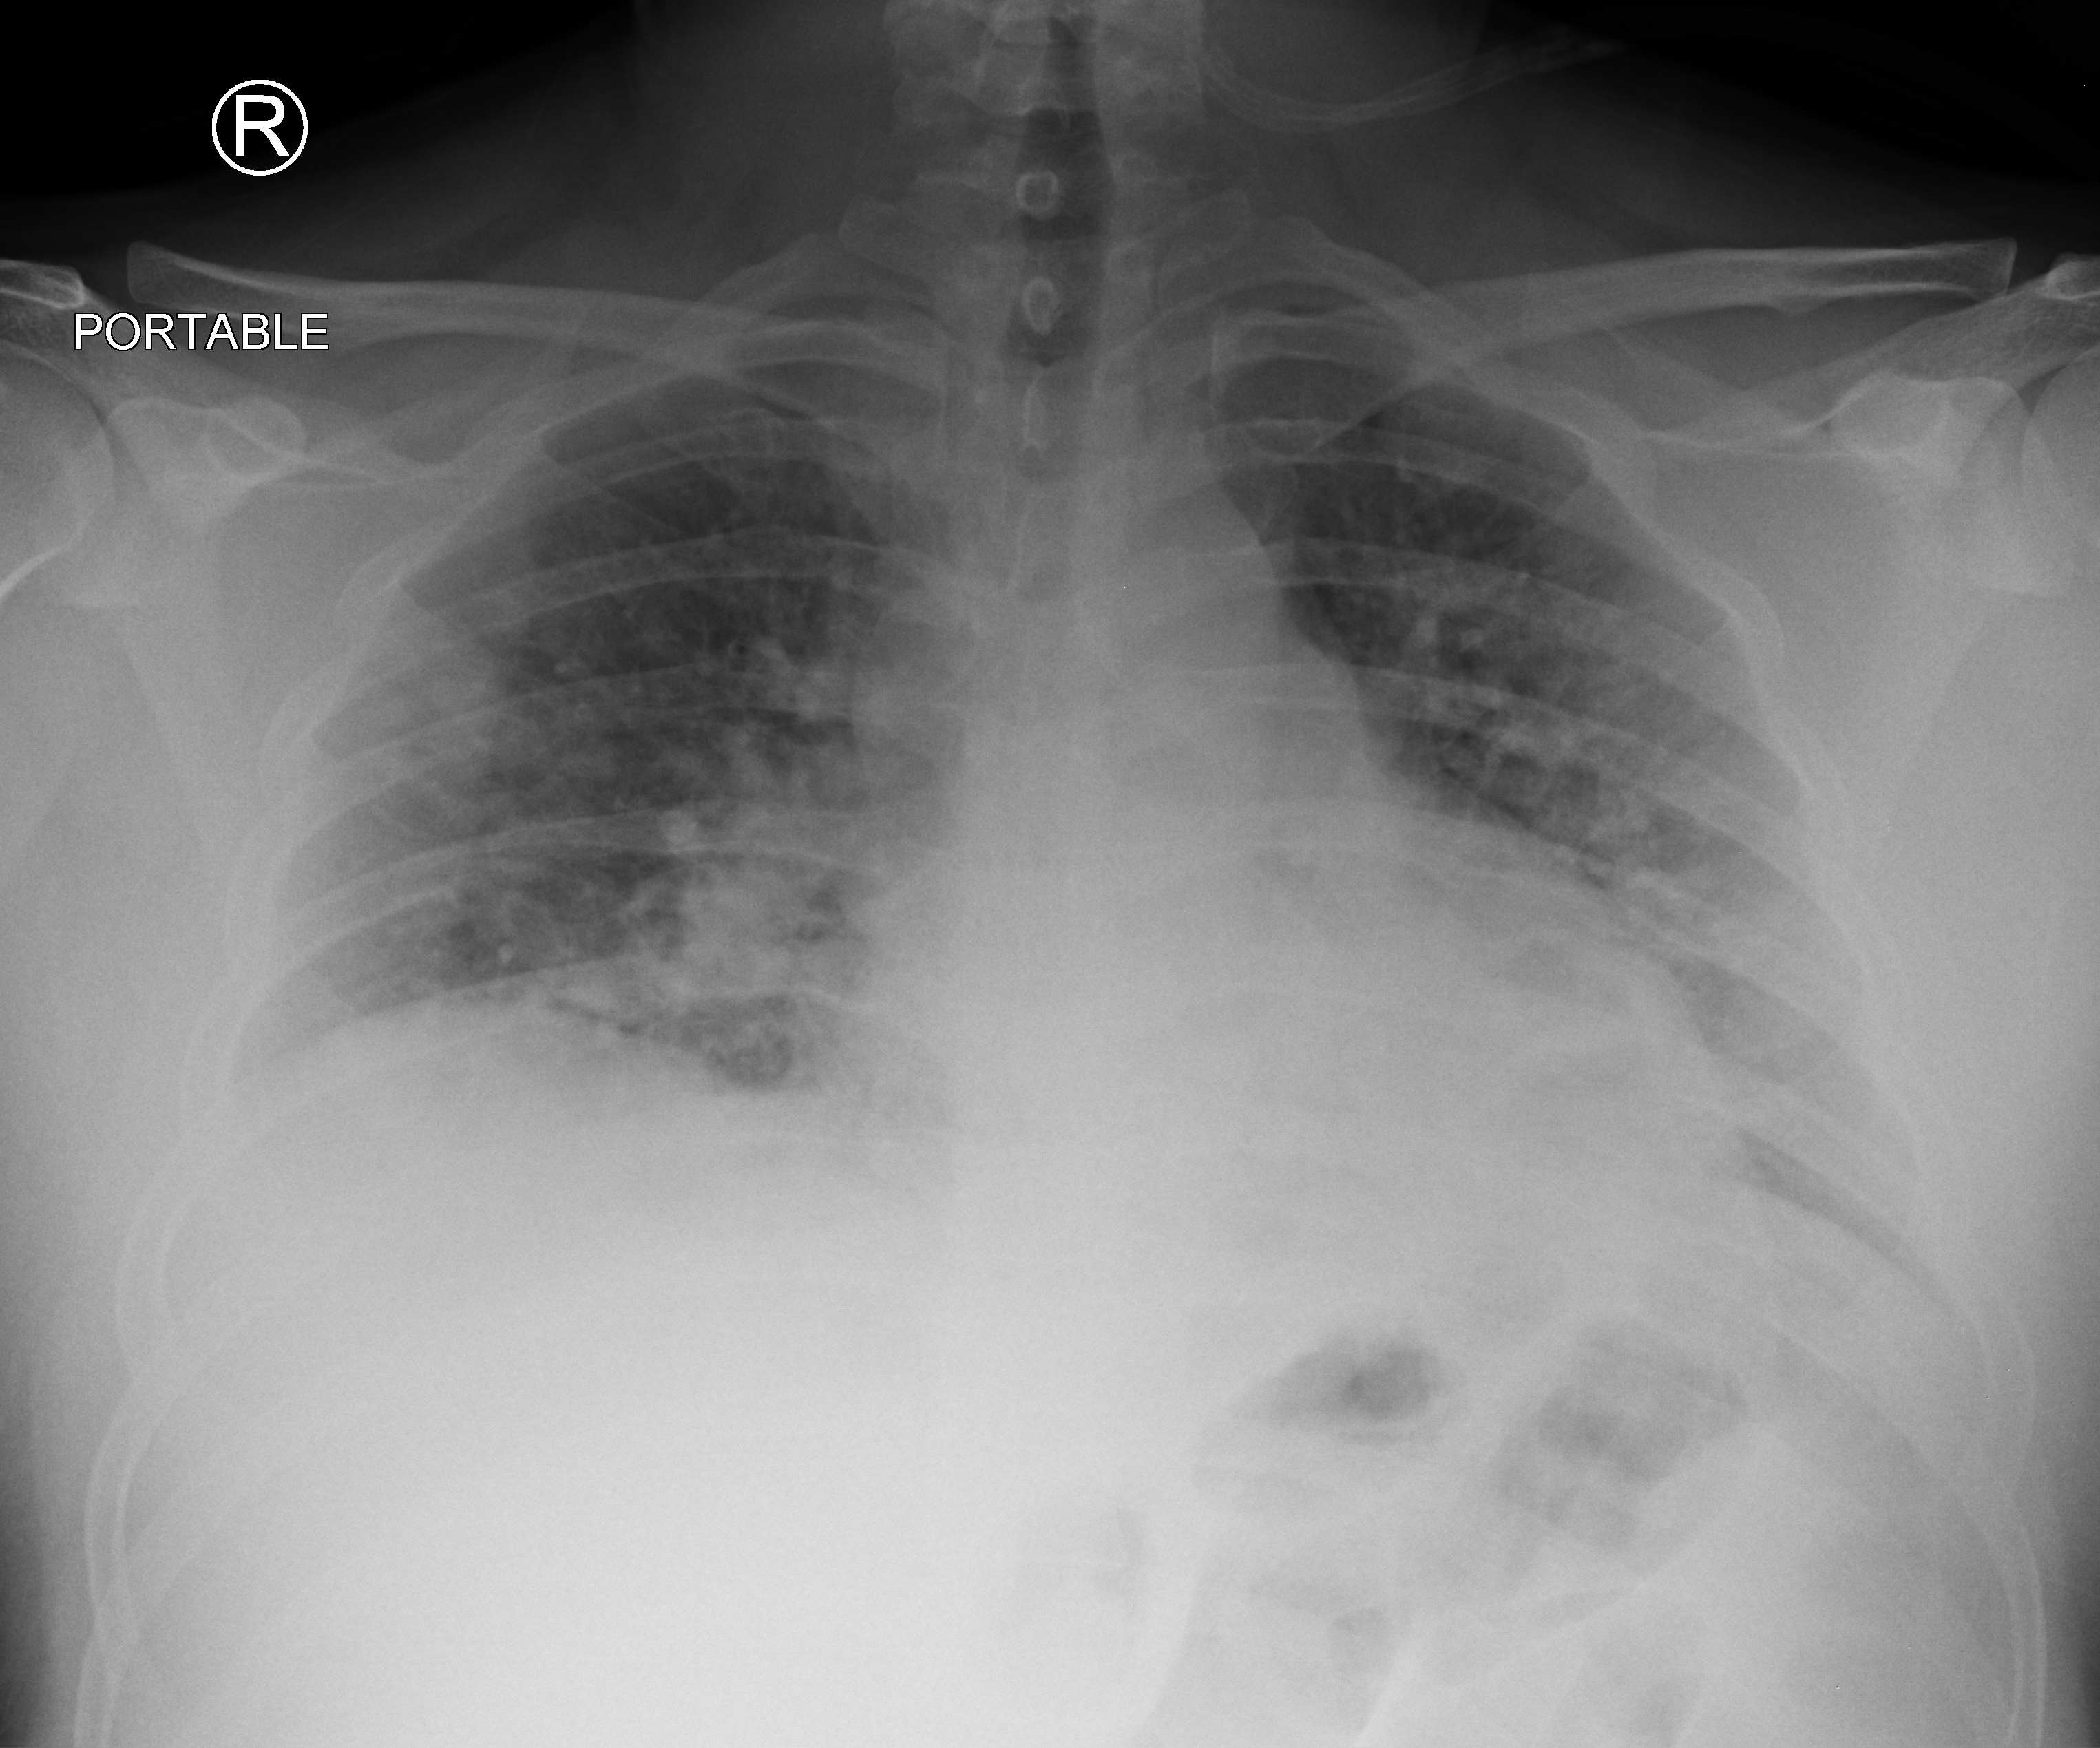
Chest X-ray, frontal view.
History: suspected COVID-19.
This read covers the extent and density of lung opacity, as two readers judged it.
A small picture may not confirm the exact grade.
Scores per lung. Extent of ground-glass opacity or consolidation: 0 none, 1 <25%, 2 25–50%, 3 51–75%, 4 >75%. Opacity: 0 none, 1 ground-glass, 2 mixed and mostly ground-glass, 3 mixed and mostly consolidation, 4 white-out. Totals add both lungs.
Reader 1: extent right 3, left 3 (total 6); opacity right 3, left 2 (total 5).
Reader 2: extent right 3, left 3 (total 6); opacity right 2, left 2 (total 4).